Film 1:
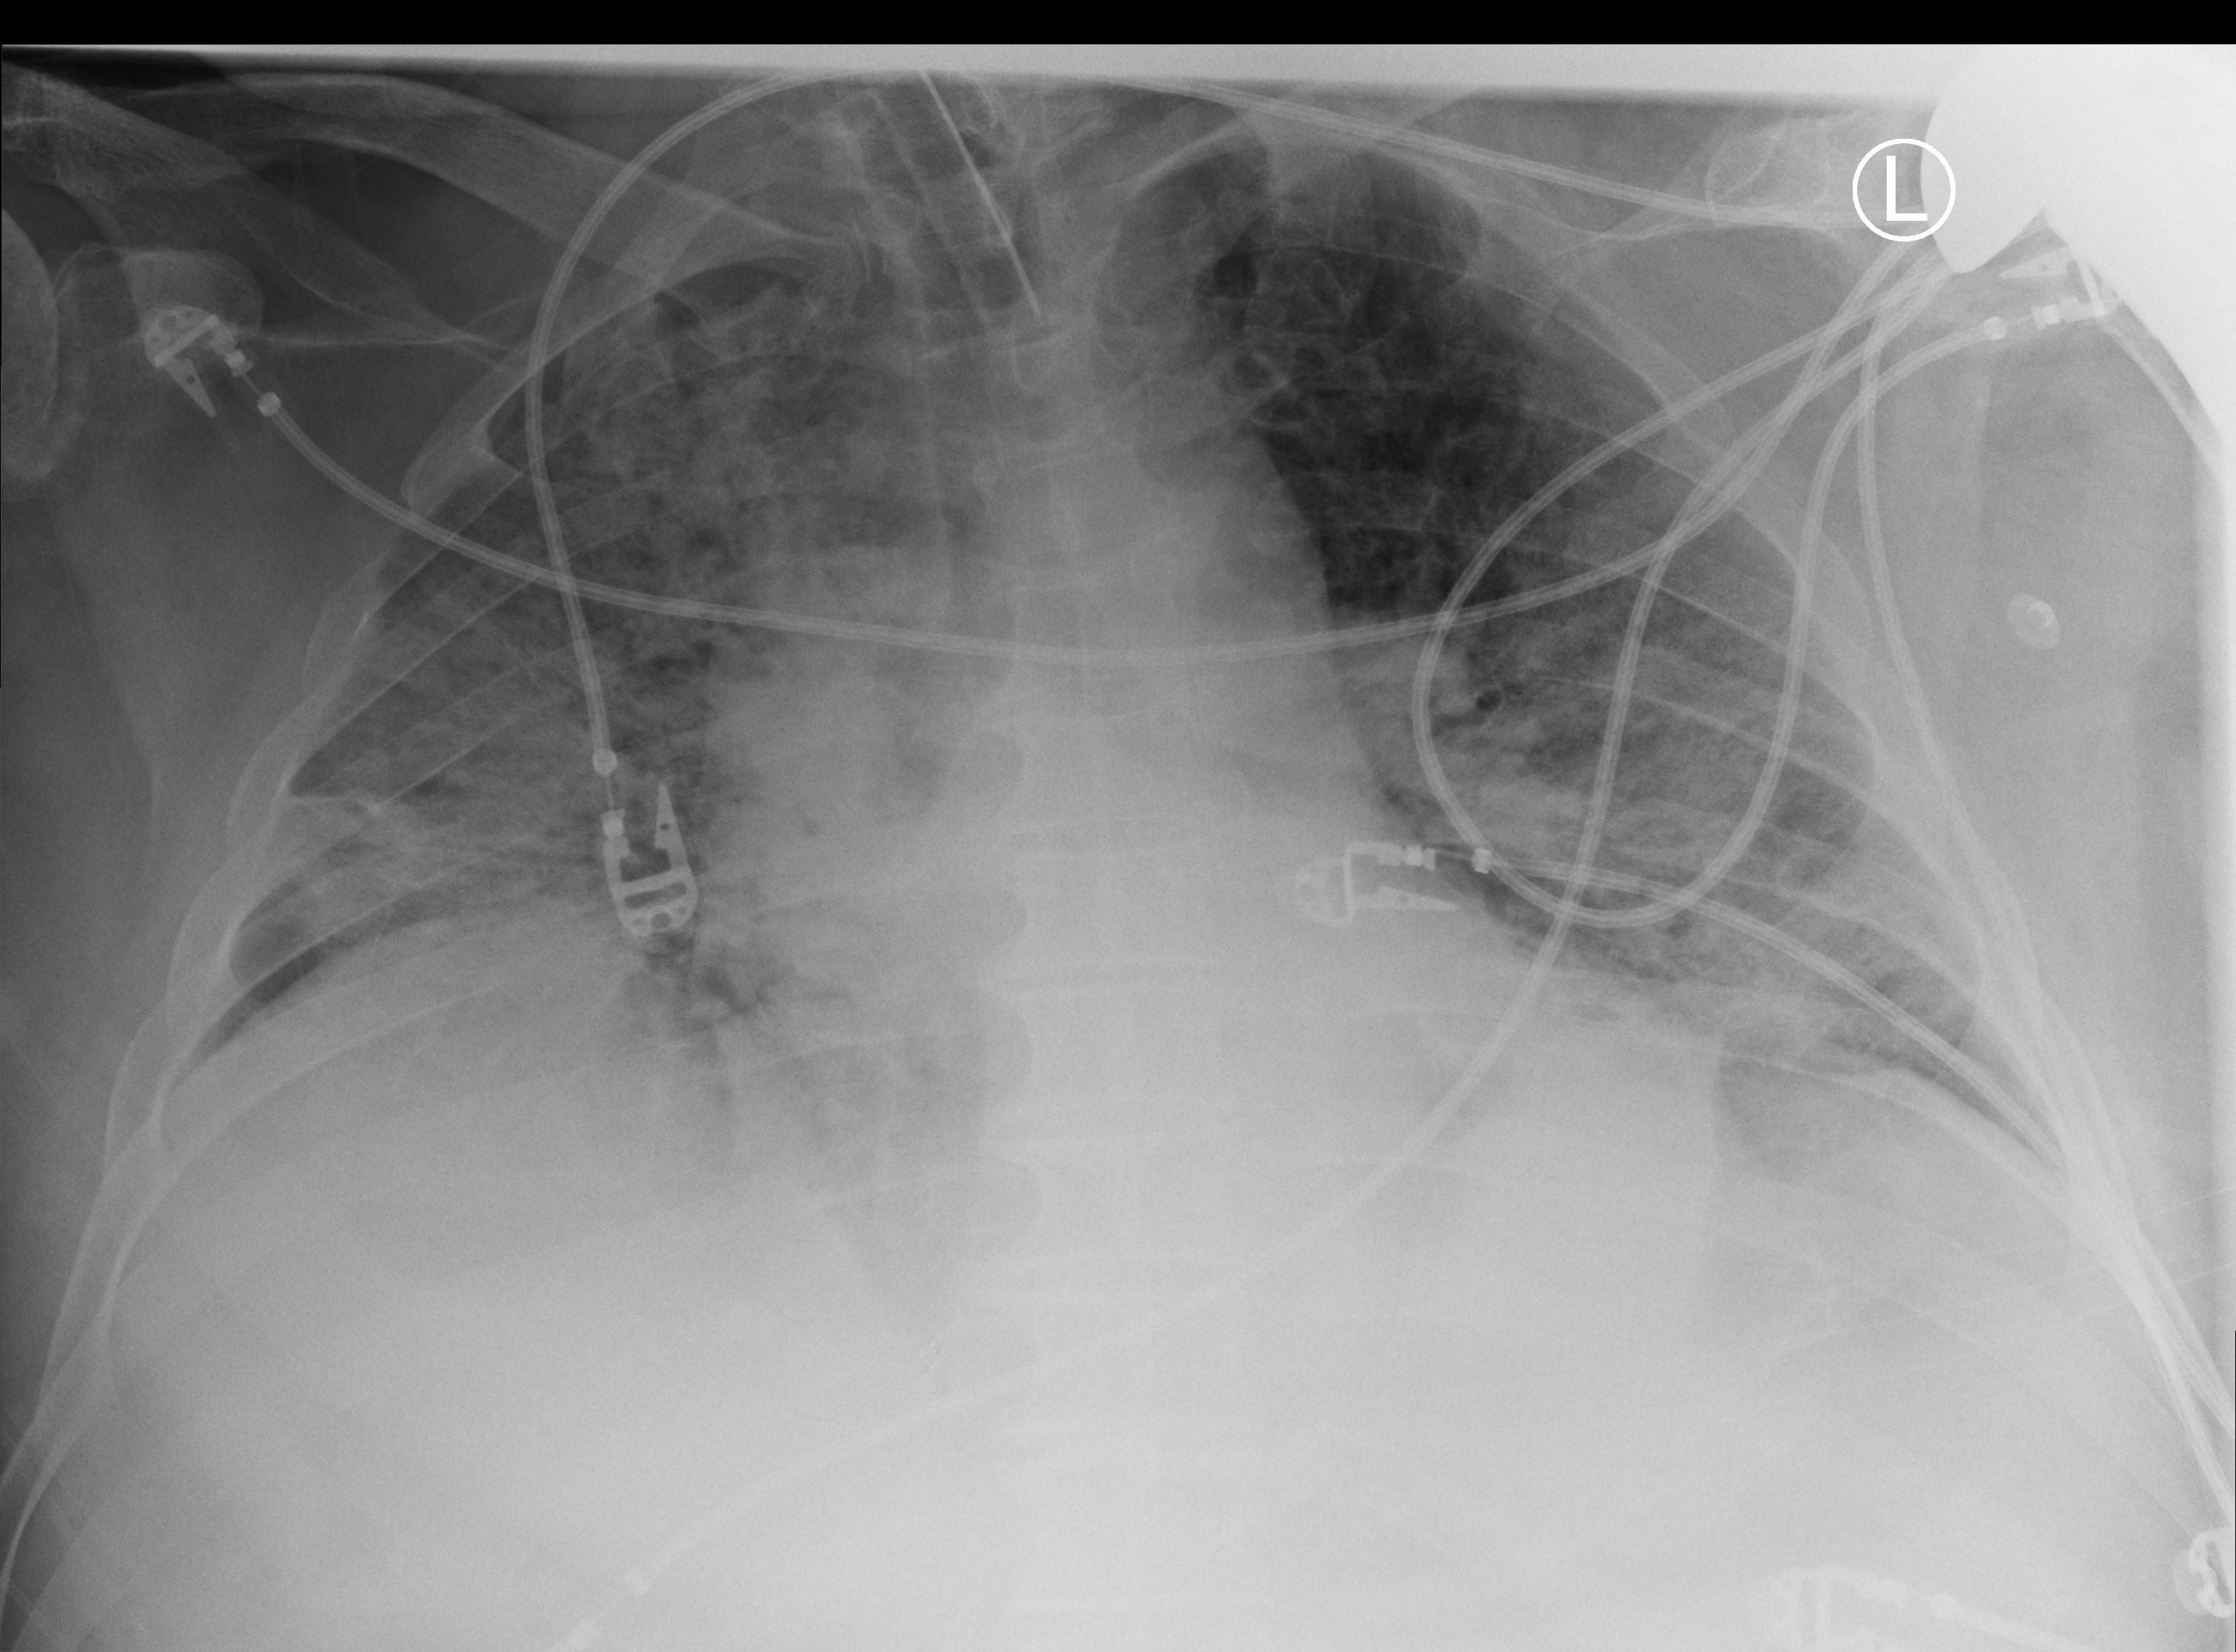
Chest X-ray, frontal view.
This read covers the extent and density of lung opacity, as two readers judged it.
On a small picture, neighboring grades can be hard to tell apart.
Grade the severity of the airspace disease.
Right lung: one reader saw ground-glass opacity, involving over 75%; the other saw mixed opacity, mostly ground-glass, involving over 75%. Left lung: mixed opacity, mostly ground-glass, involving 51–100% (readers differ).
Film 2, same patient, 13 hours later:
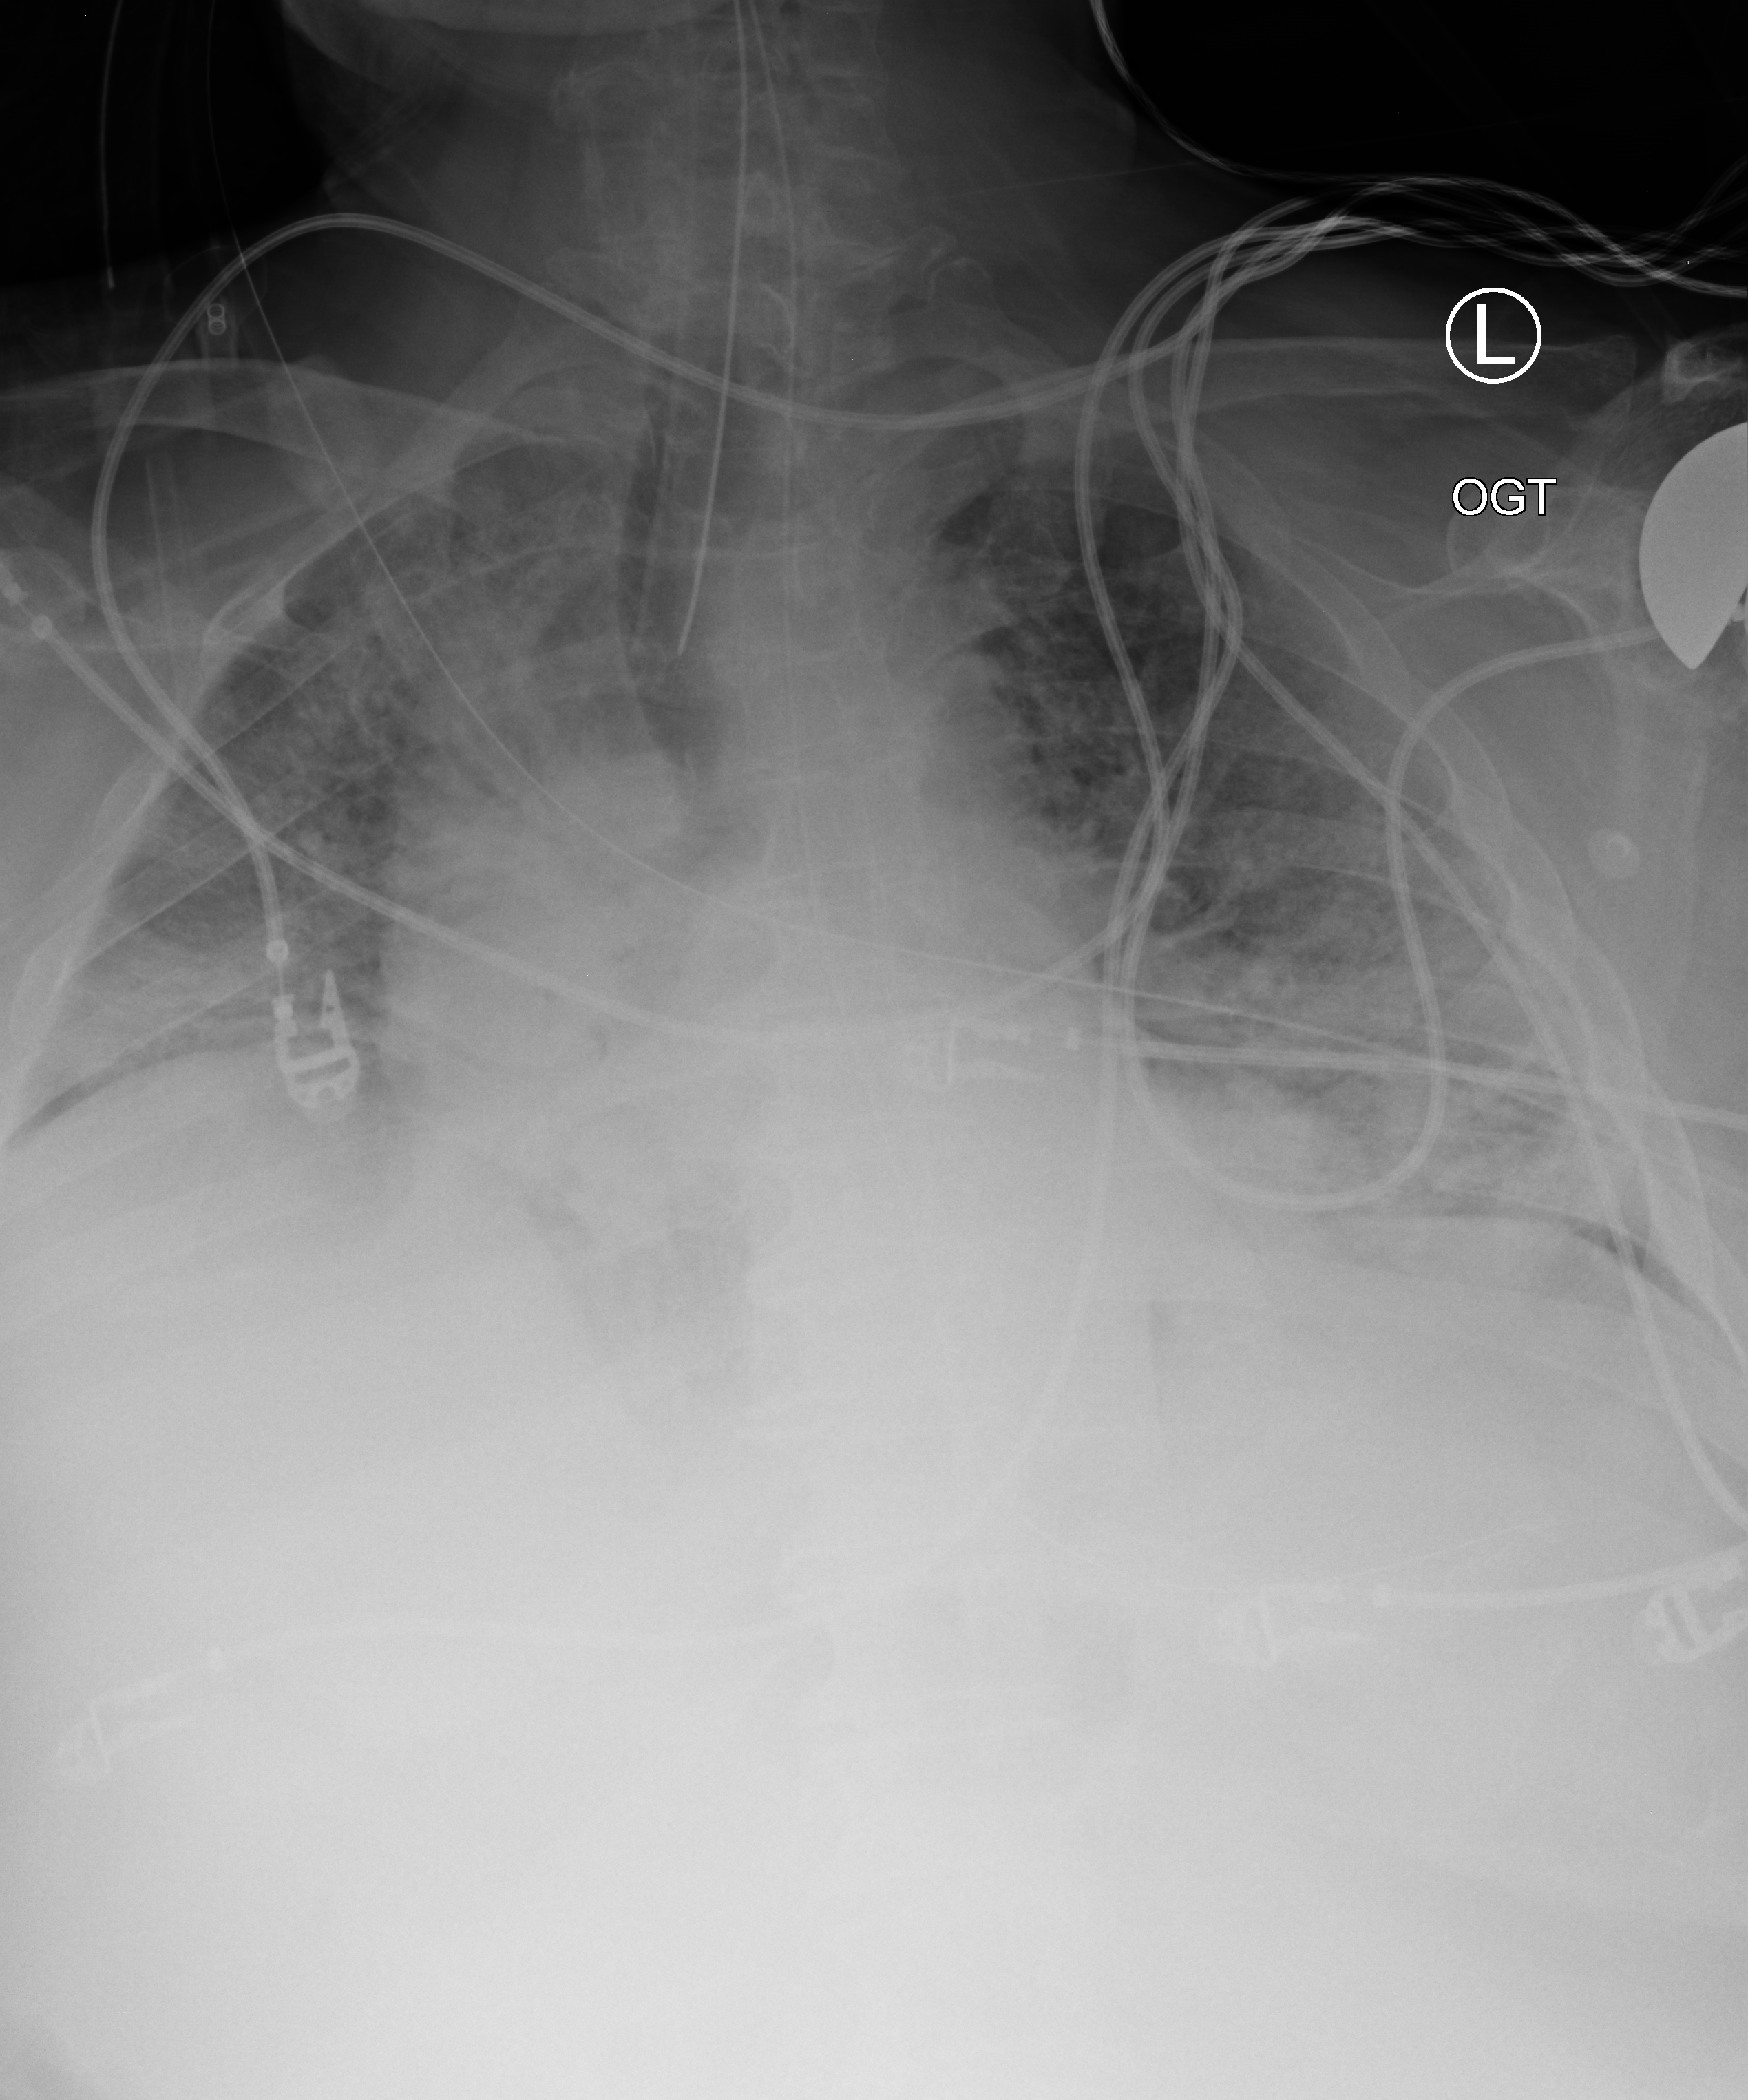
Right lung: mixed opacity, mostly ground-glass, involving 51–100% (readers differ). Left lung: mixed opacity, mostly ground-glass, involving 51–100% (readers differ).
From the first film to the last, mean total extent fell from 7.5 to 7 of 8.